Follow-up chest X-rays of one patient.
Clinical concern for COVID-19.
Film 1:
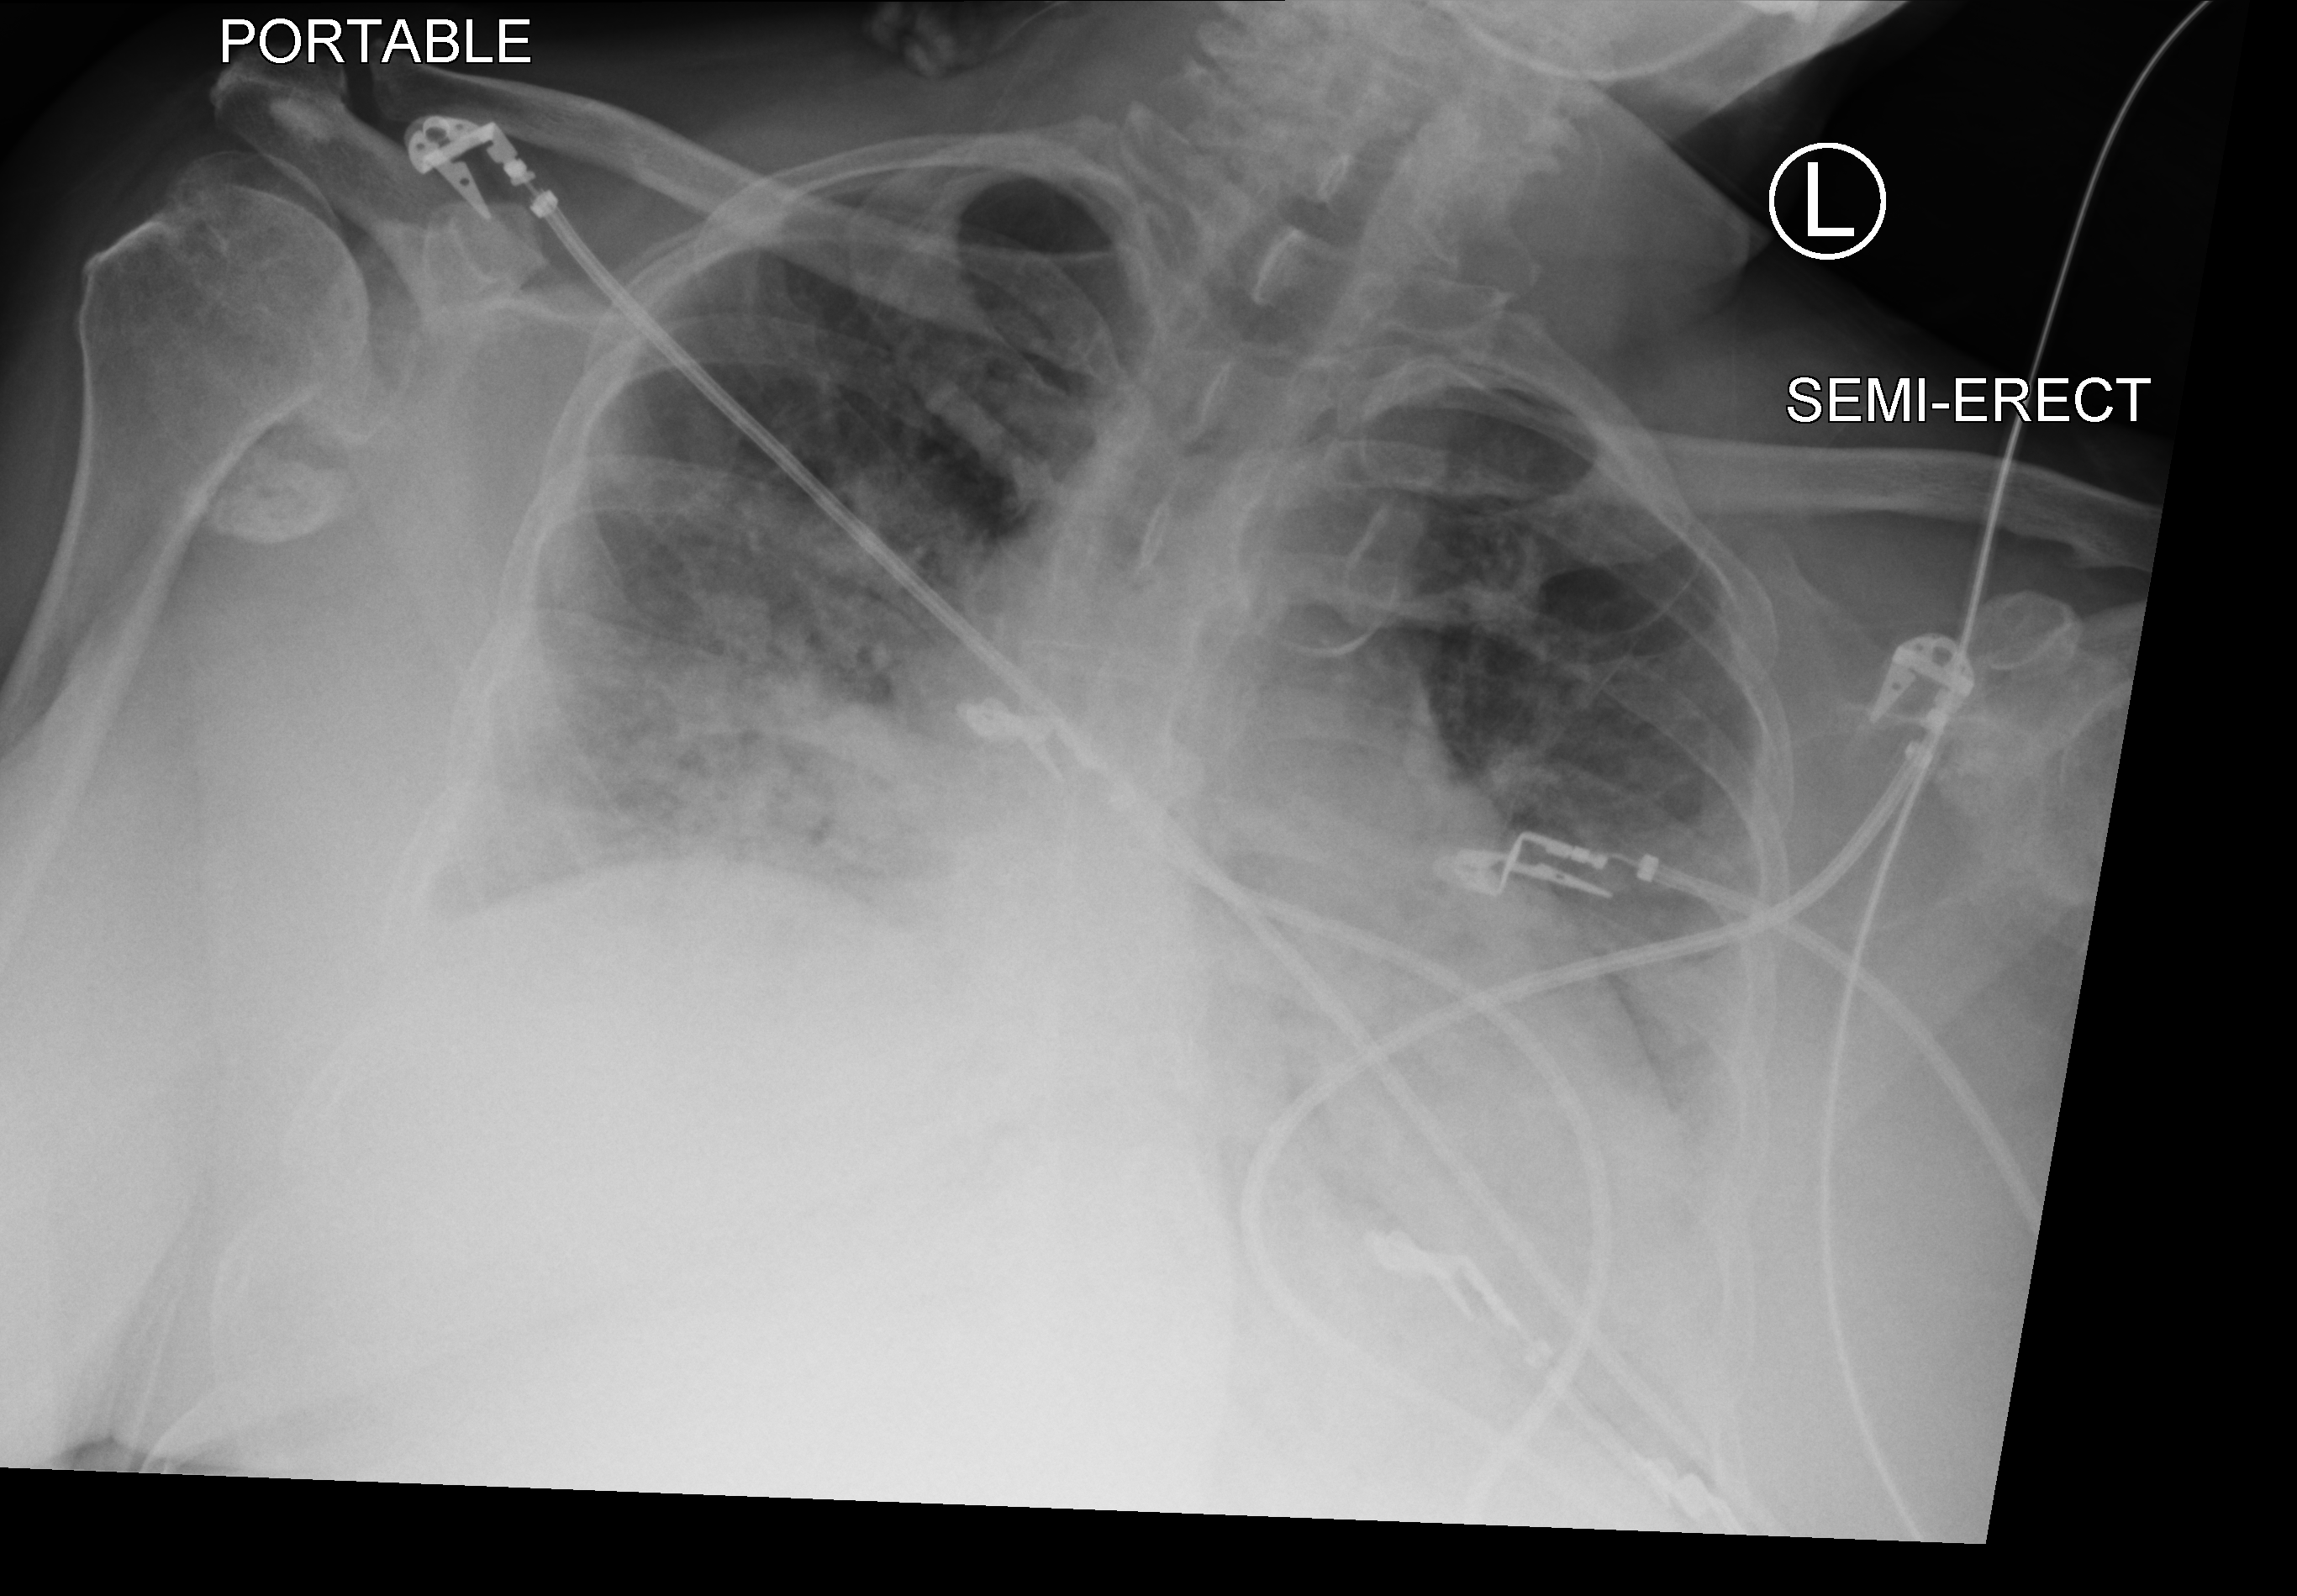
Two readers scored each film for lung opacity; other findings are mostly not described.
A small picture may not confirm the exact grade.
Right lung: mixed opacity, mostly ground-glass, involving 51–75%. Left lung: mixed opacity, mostly ground-glass, involving 25–75% (readers differ).
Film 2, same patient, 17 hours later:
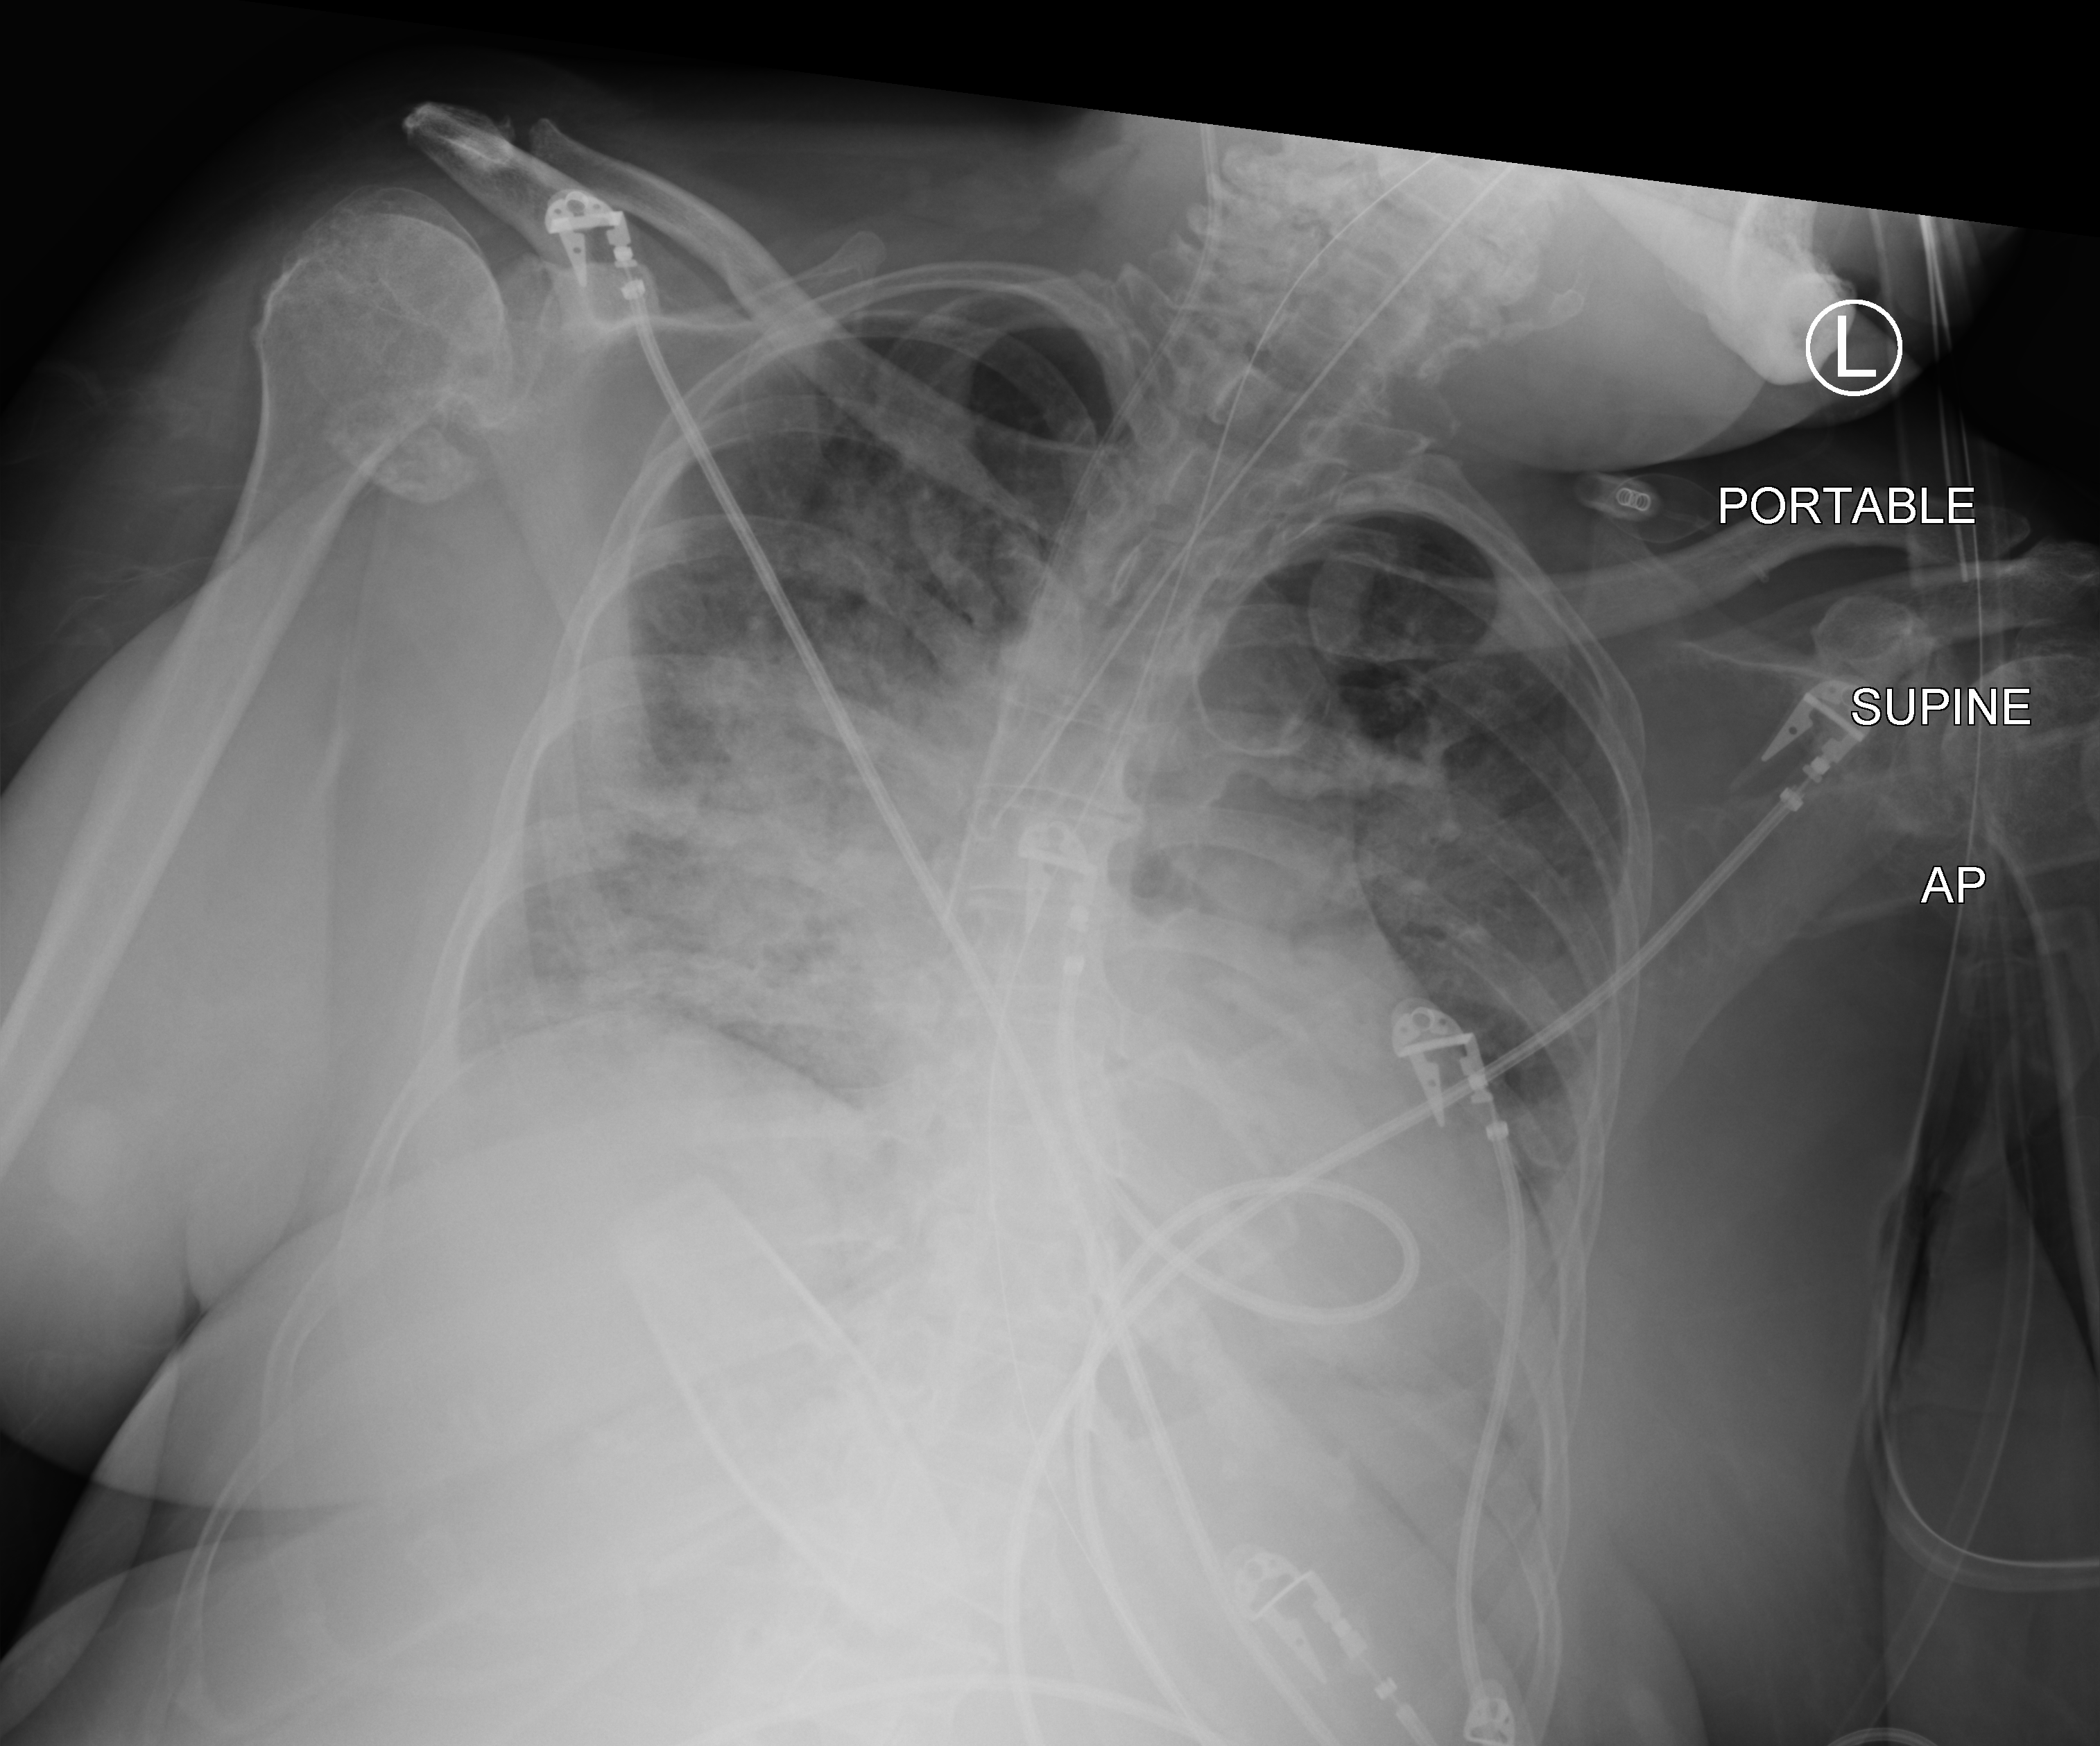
Right lung: mixed opacity, mostly consolidation, involving over 75%. Left lung: mixed opacity, mostly ground-glass, involving 51–100% (readers differ).
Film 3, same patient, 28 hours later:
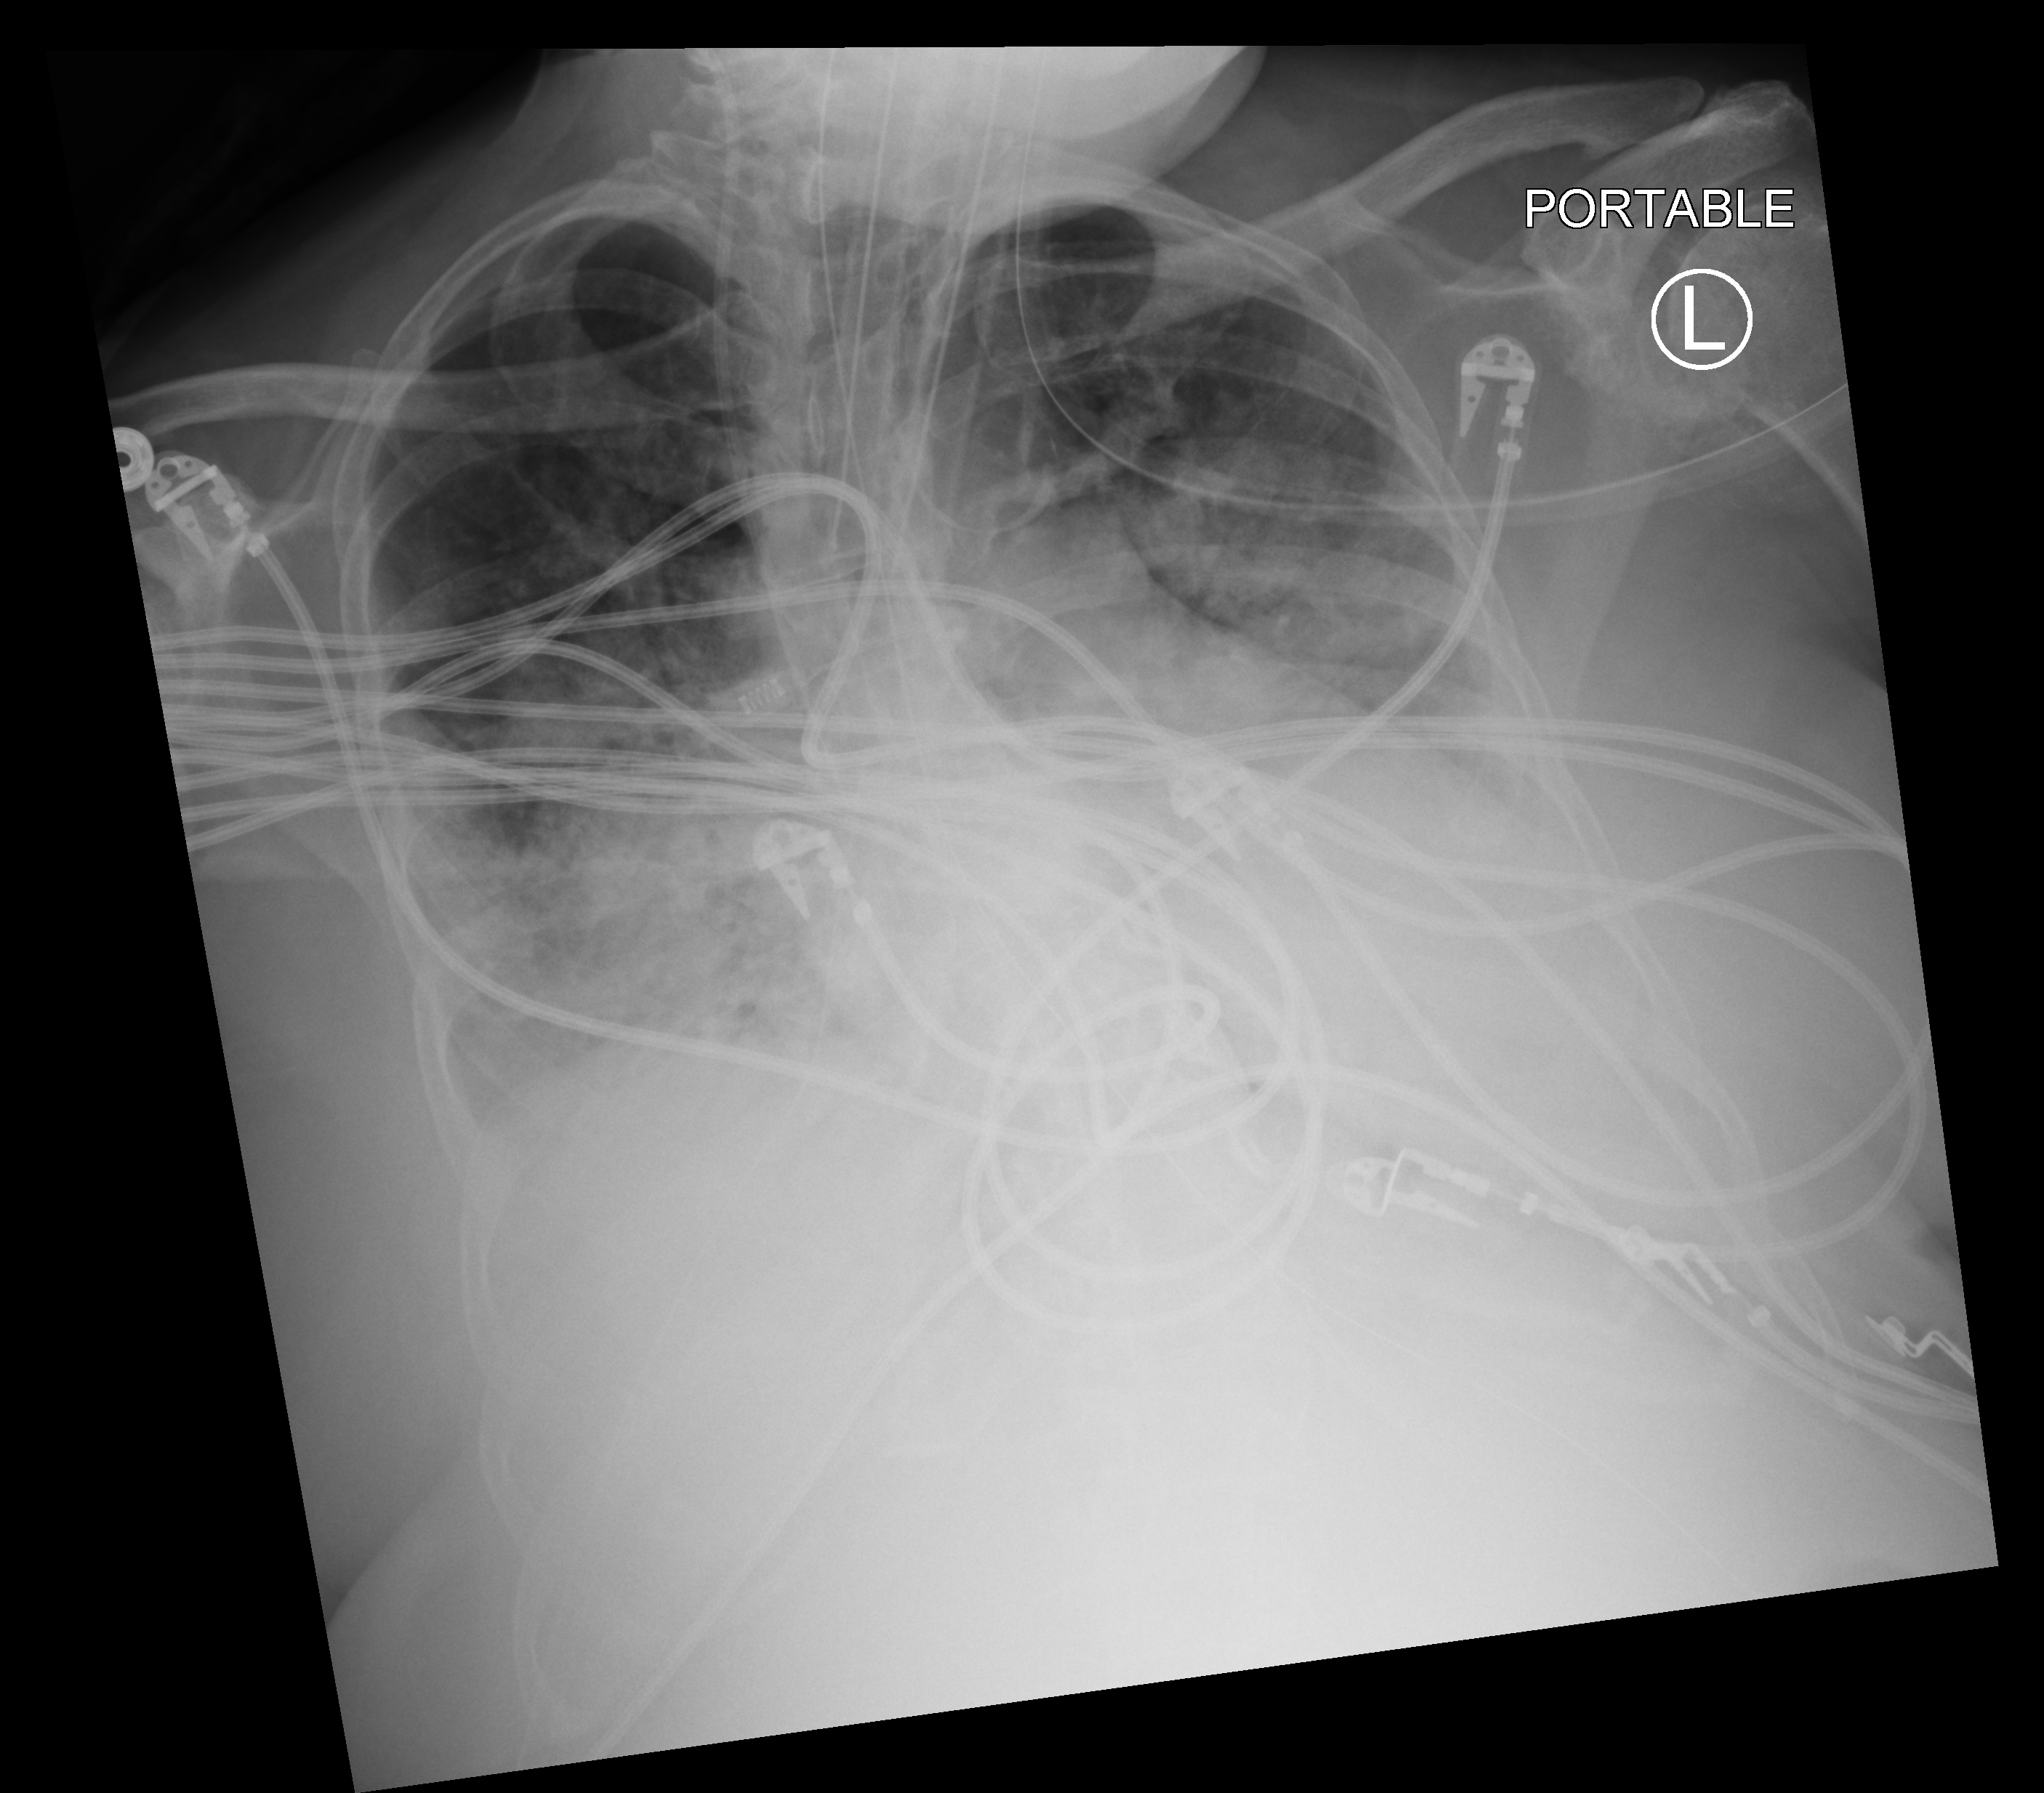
Right lung: mixed opacity, mostly consolidation, involving 51–75%. Left lung: mixed opacity, mostly ground-glass, involving over 75%.
Mean total extent rose from 5.5 of 8 on the first film to 7 on the last.